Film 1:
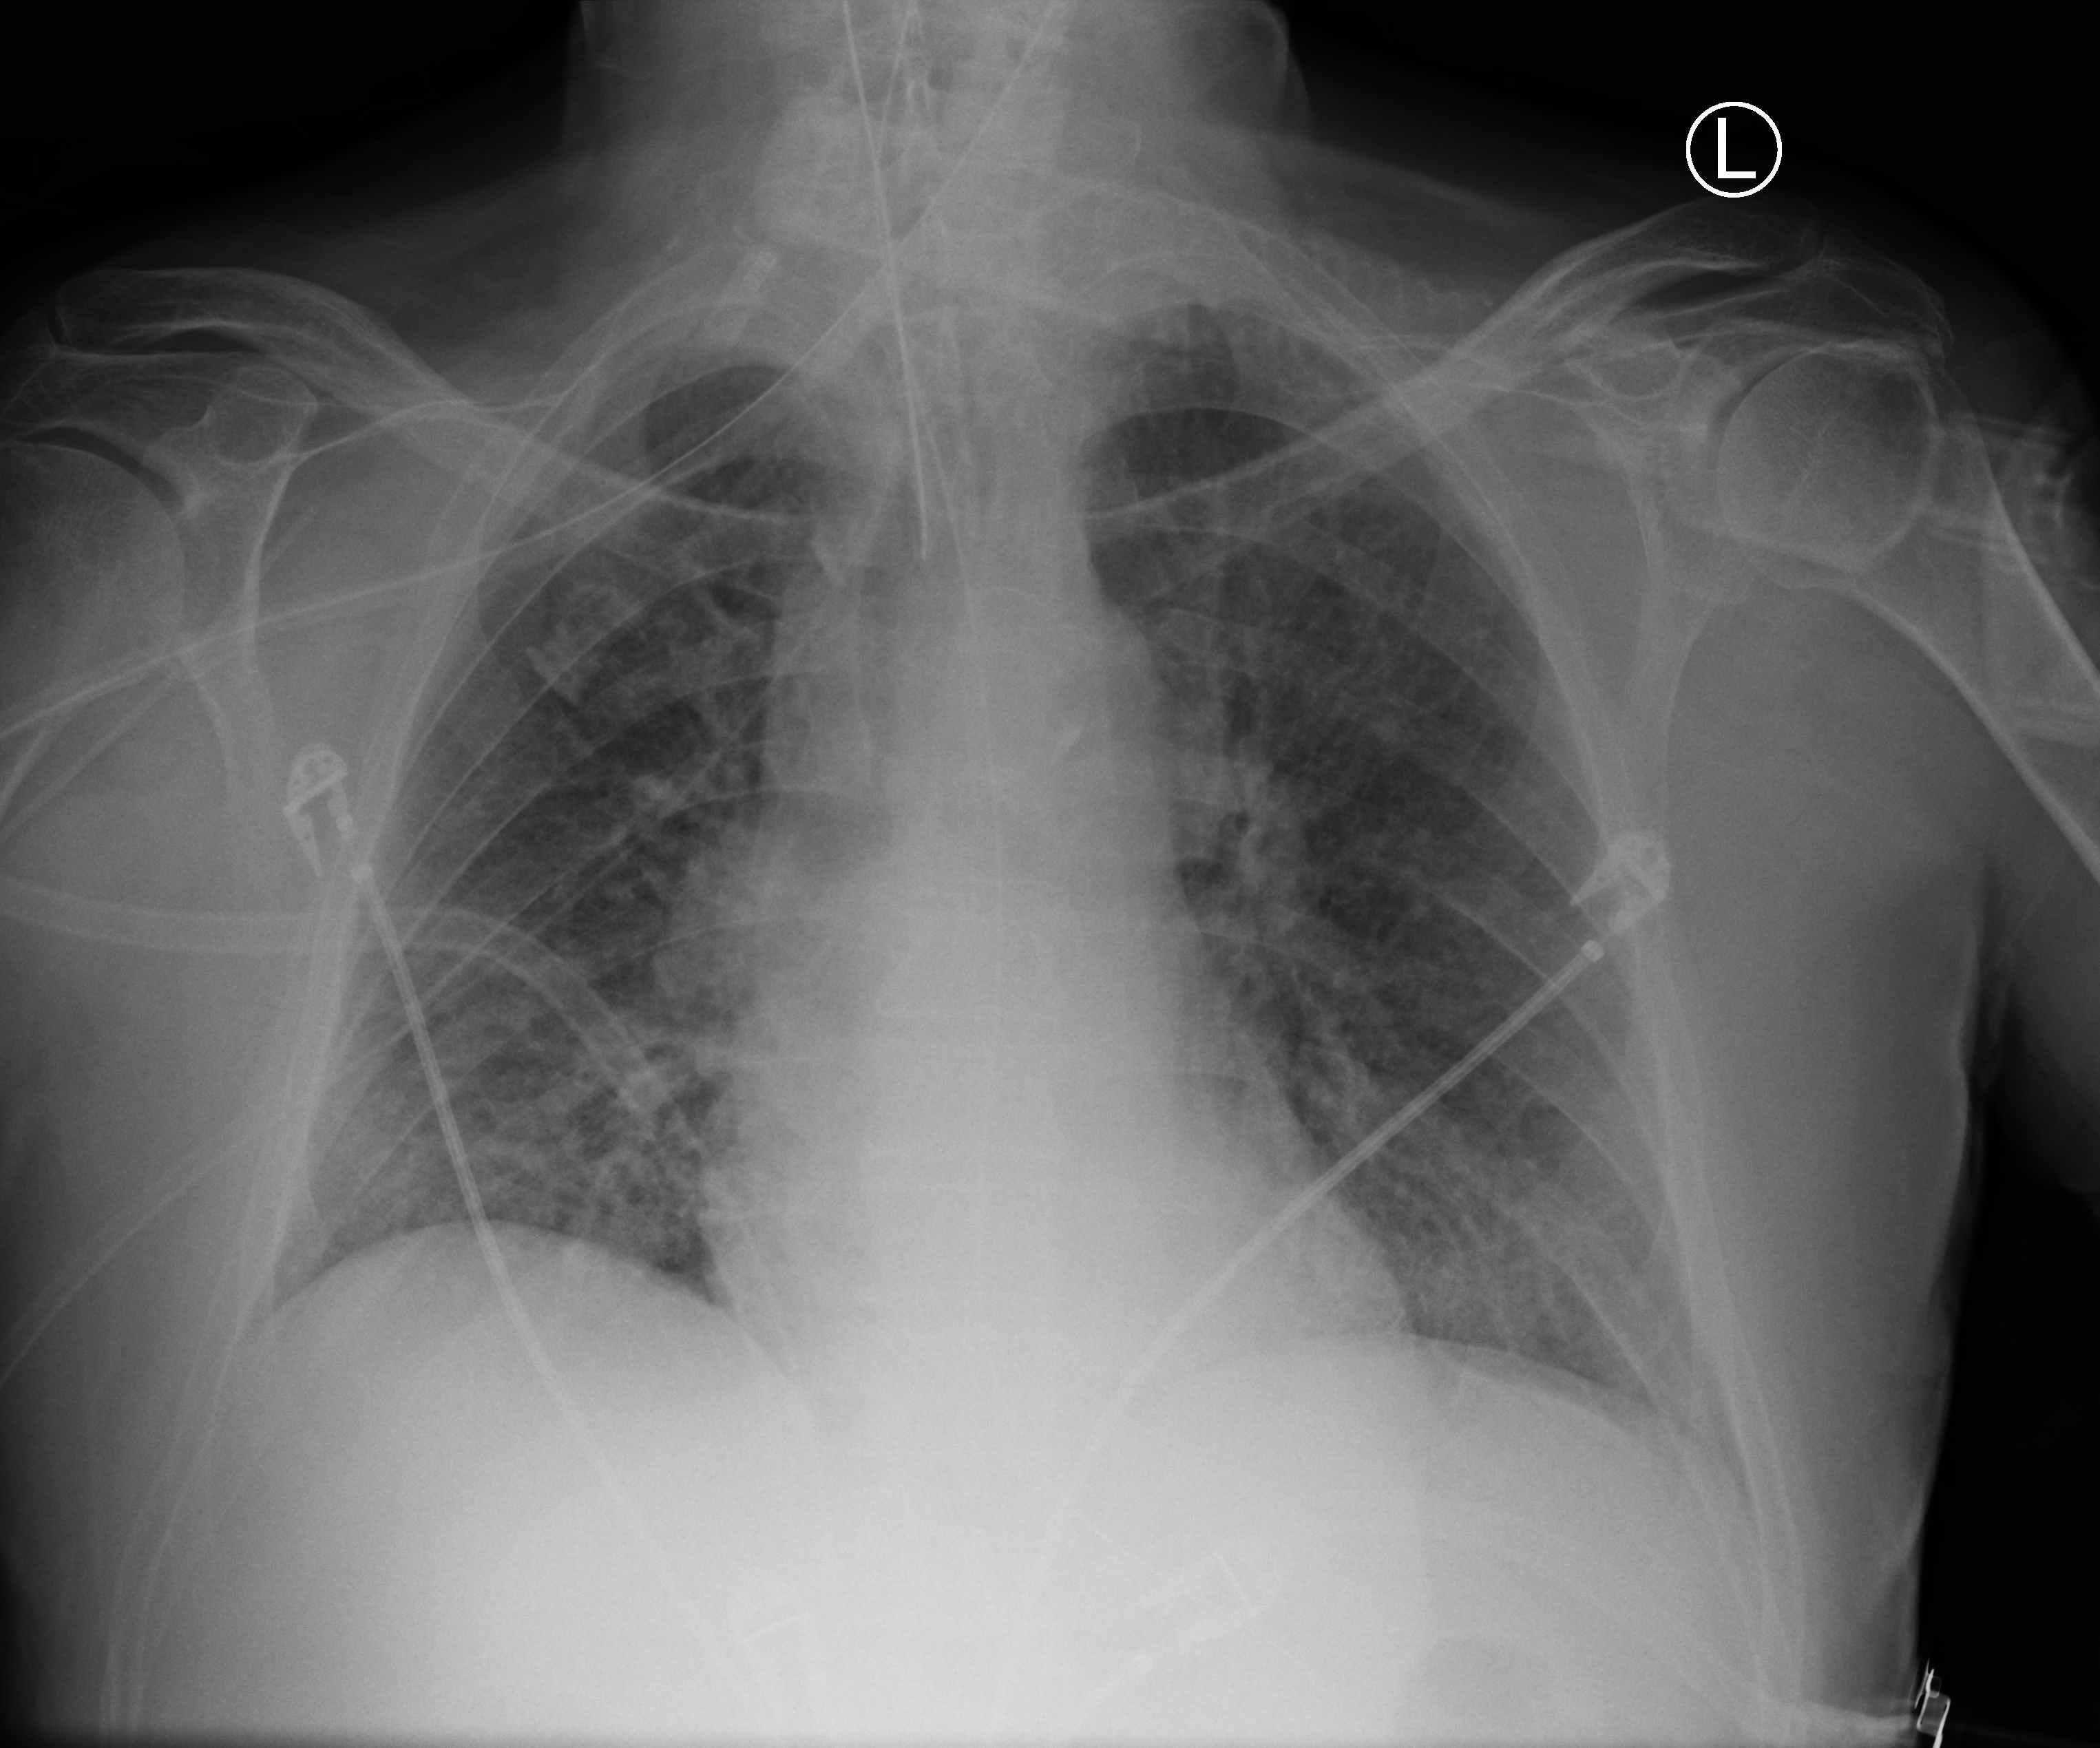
Frontal chest radiograph.
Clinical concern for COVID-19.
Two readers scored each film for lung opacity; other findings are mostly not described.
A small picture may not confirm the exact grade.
Right lung: one reader saw ground-glass opacity, involving 25–50%; the other saw mixed opacity, mostly ground-glass, involving 25–50%. Left lung: one reader saw ground-glass opacity, involving under 25%; the other saw mixed opacity, mostly ground-glass, involving 25–50%.
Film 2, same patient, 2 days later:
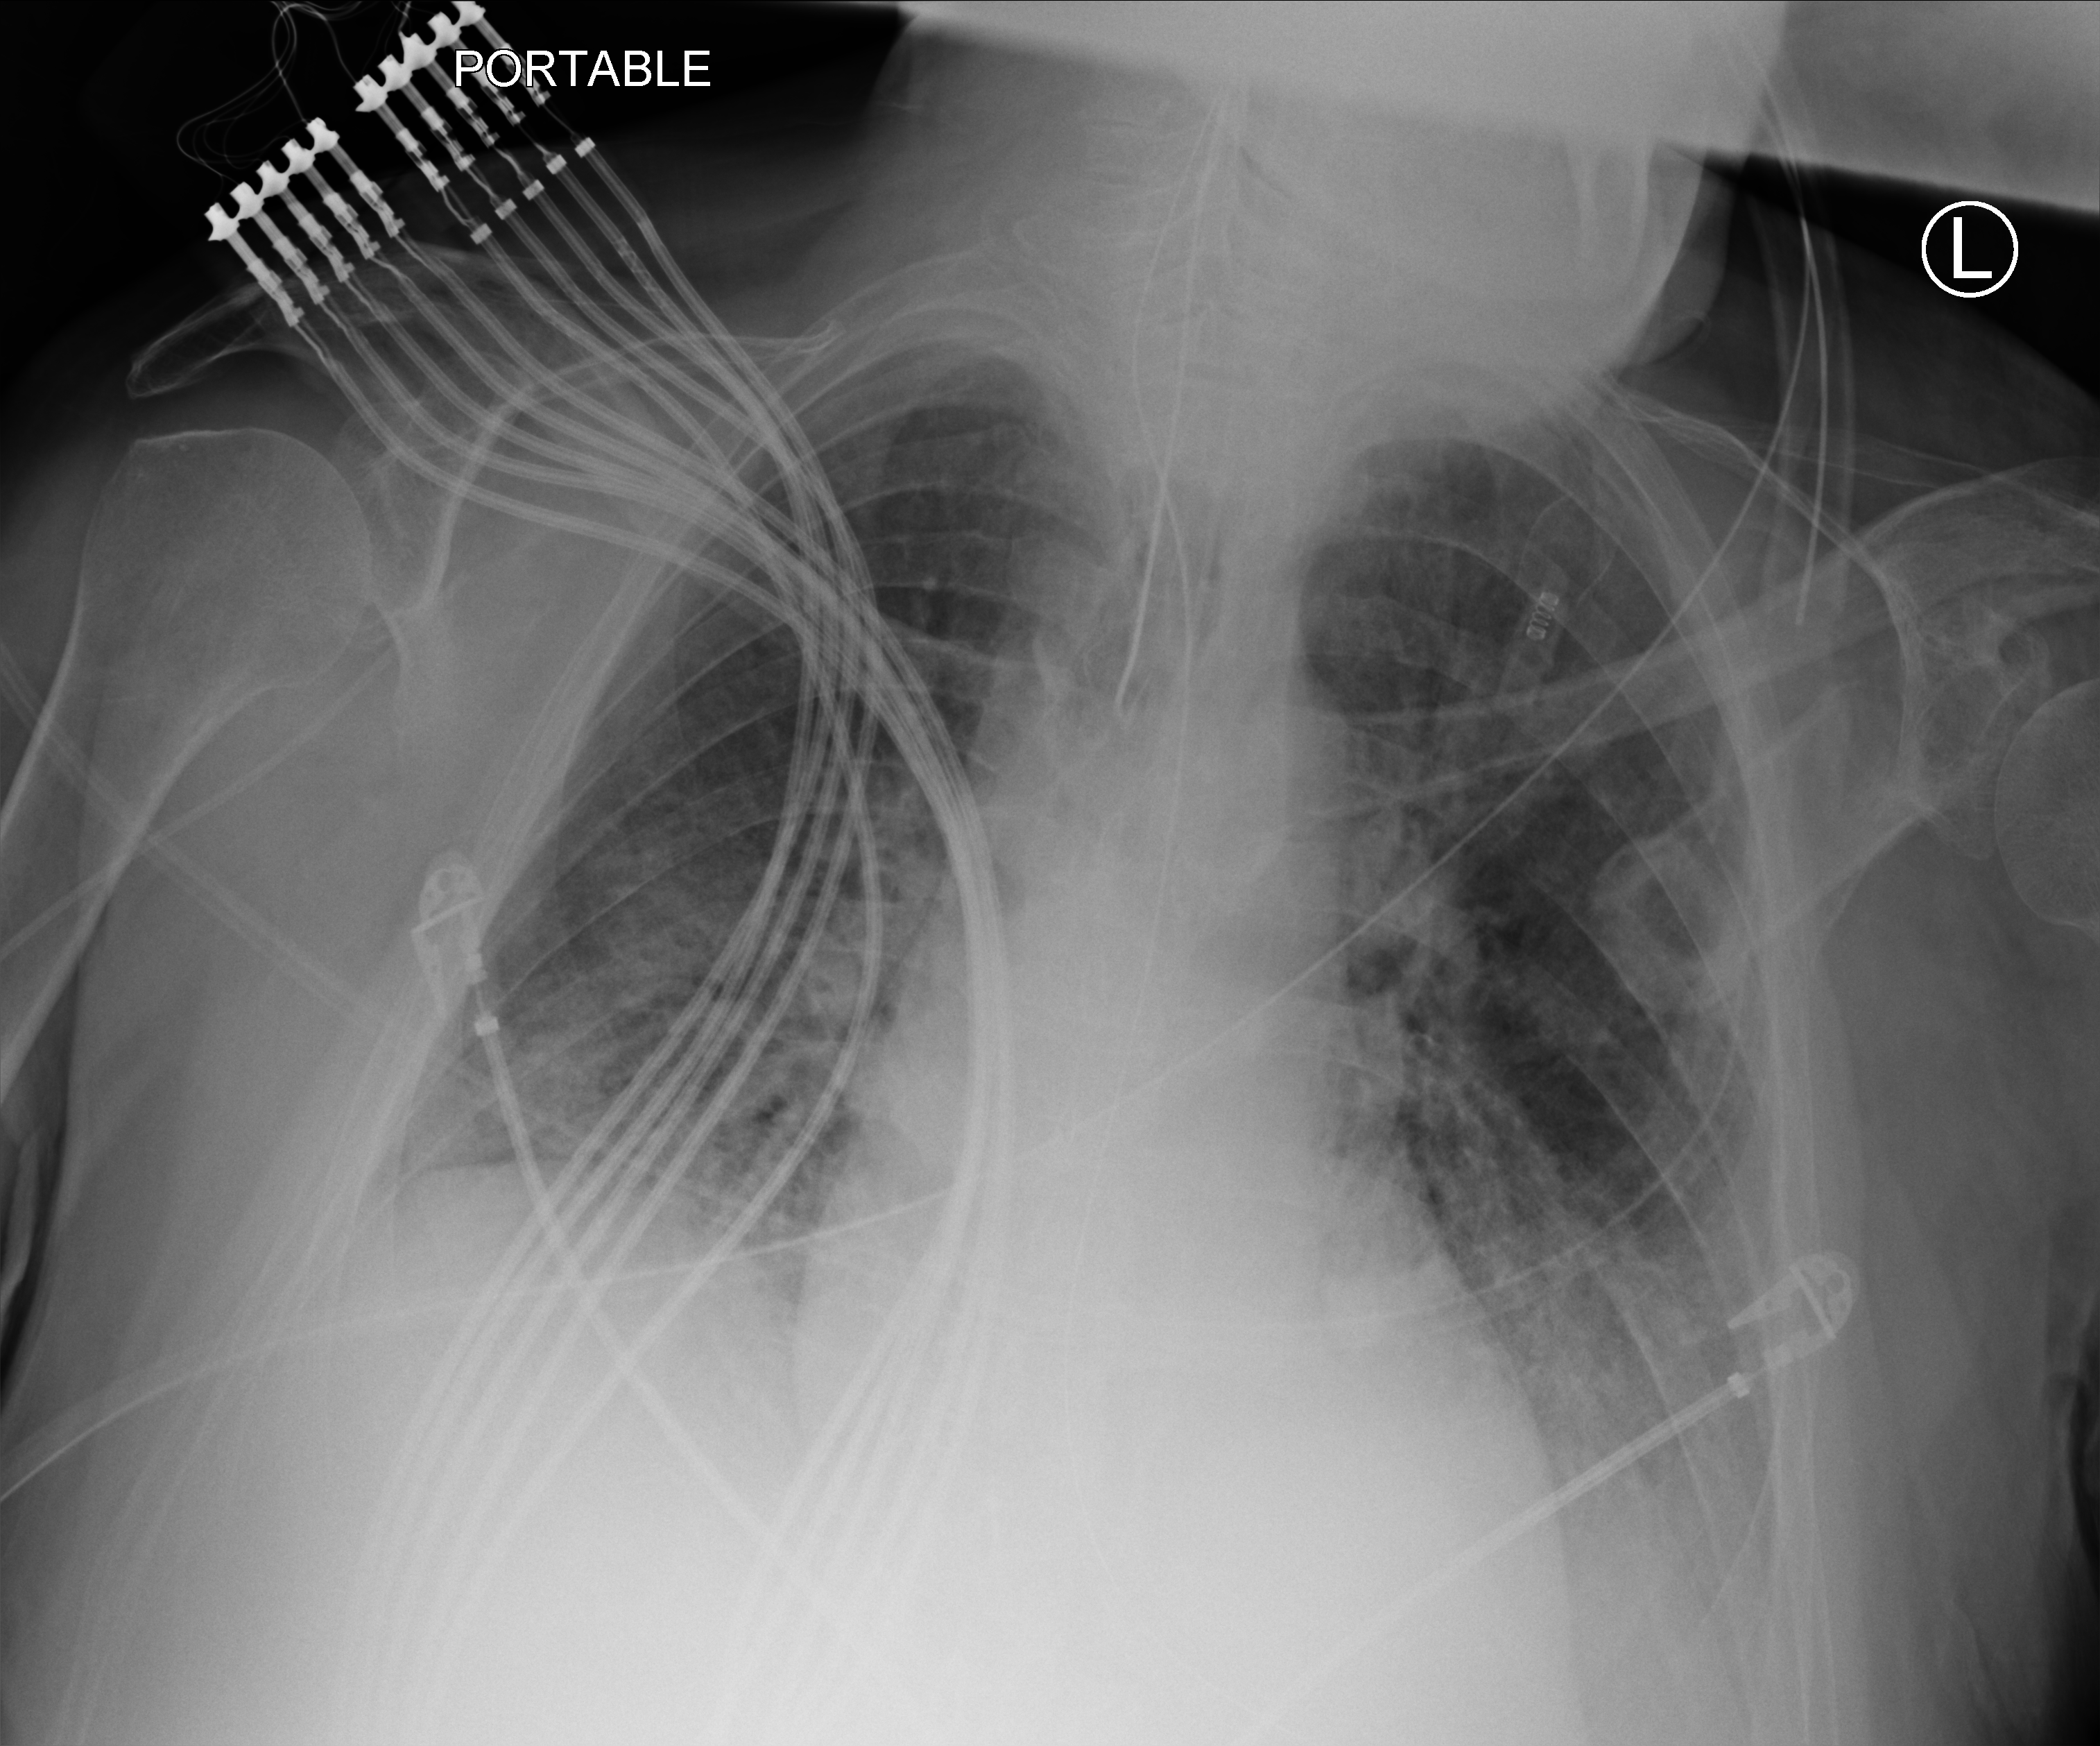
Right lung: one reader saw ground-glass opacity, involving 25–50%; the other saw mixed opacity, mostly ground-glass, involving 25–50%. Left lung: mixed opacity, mostly ground-glass, involving up to 50% (readers differ).
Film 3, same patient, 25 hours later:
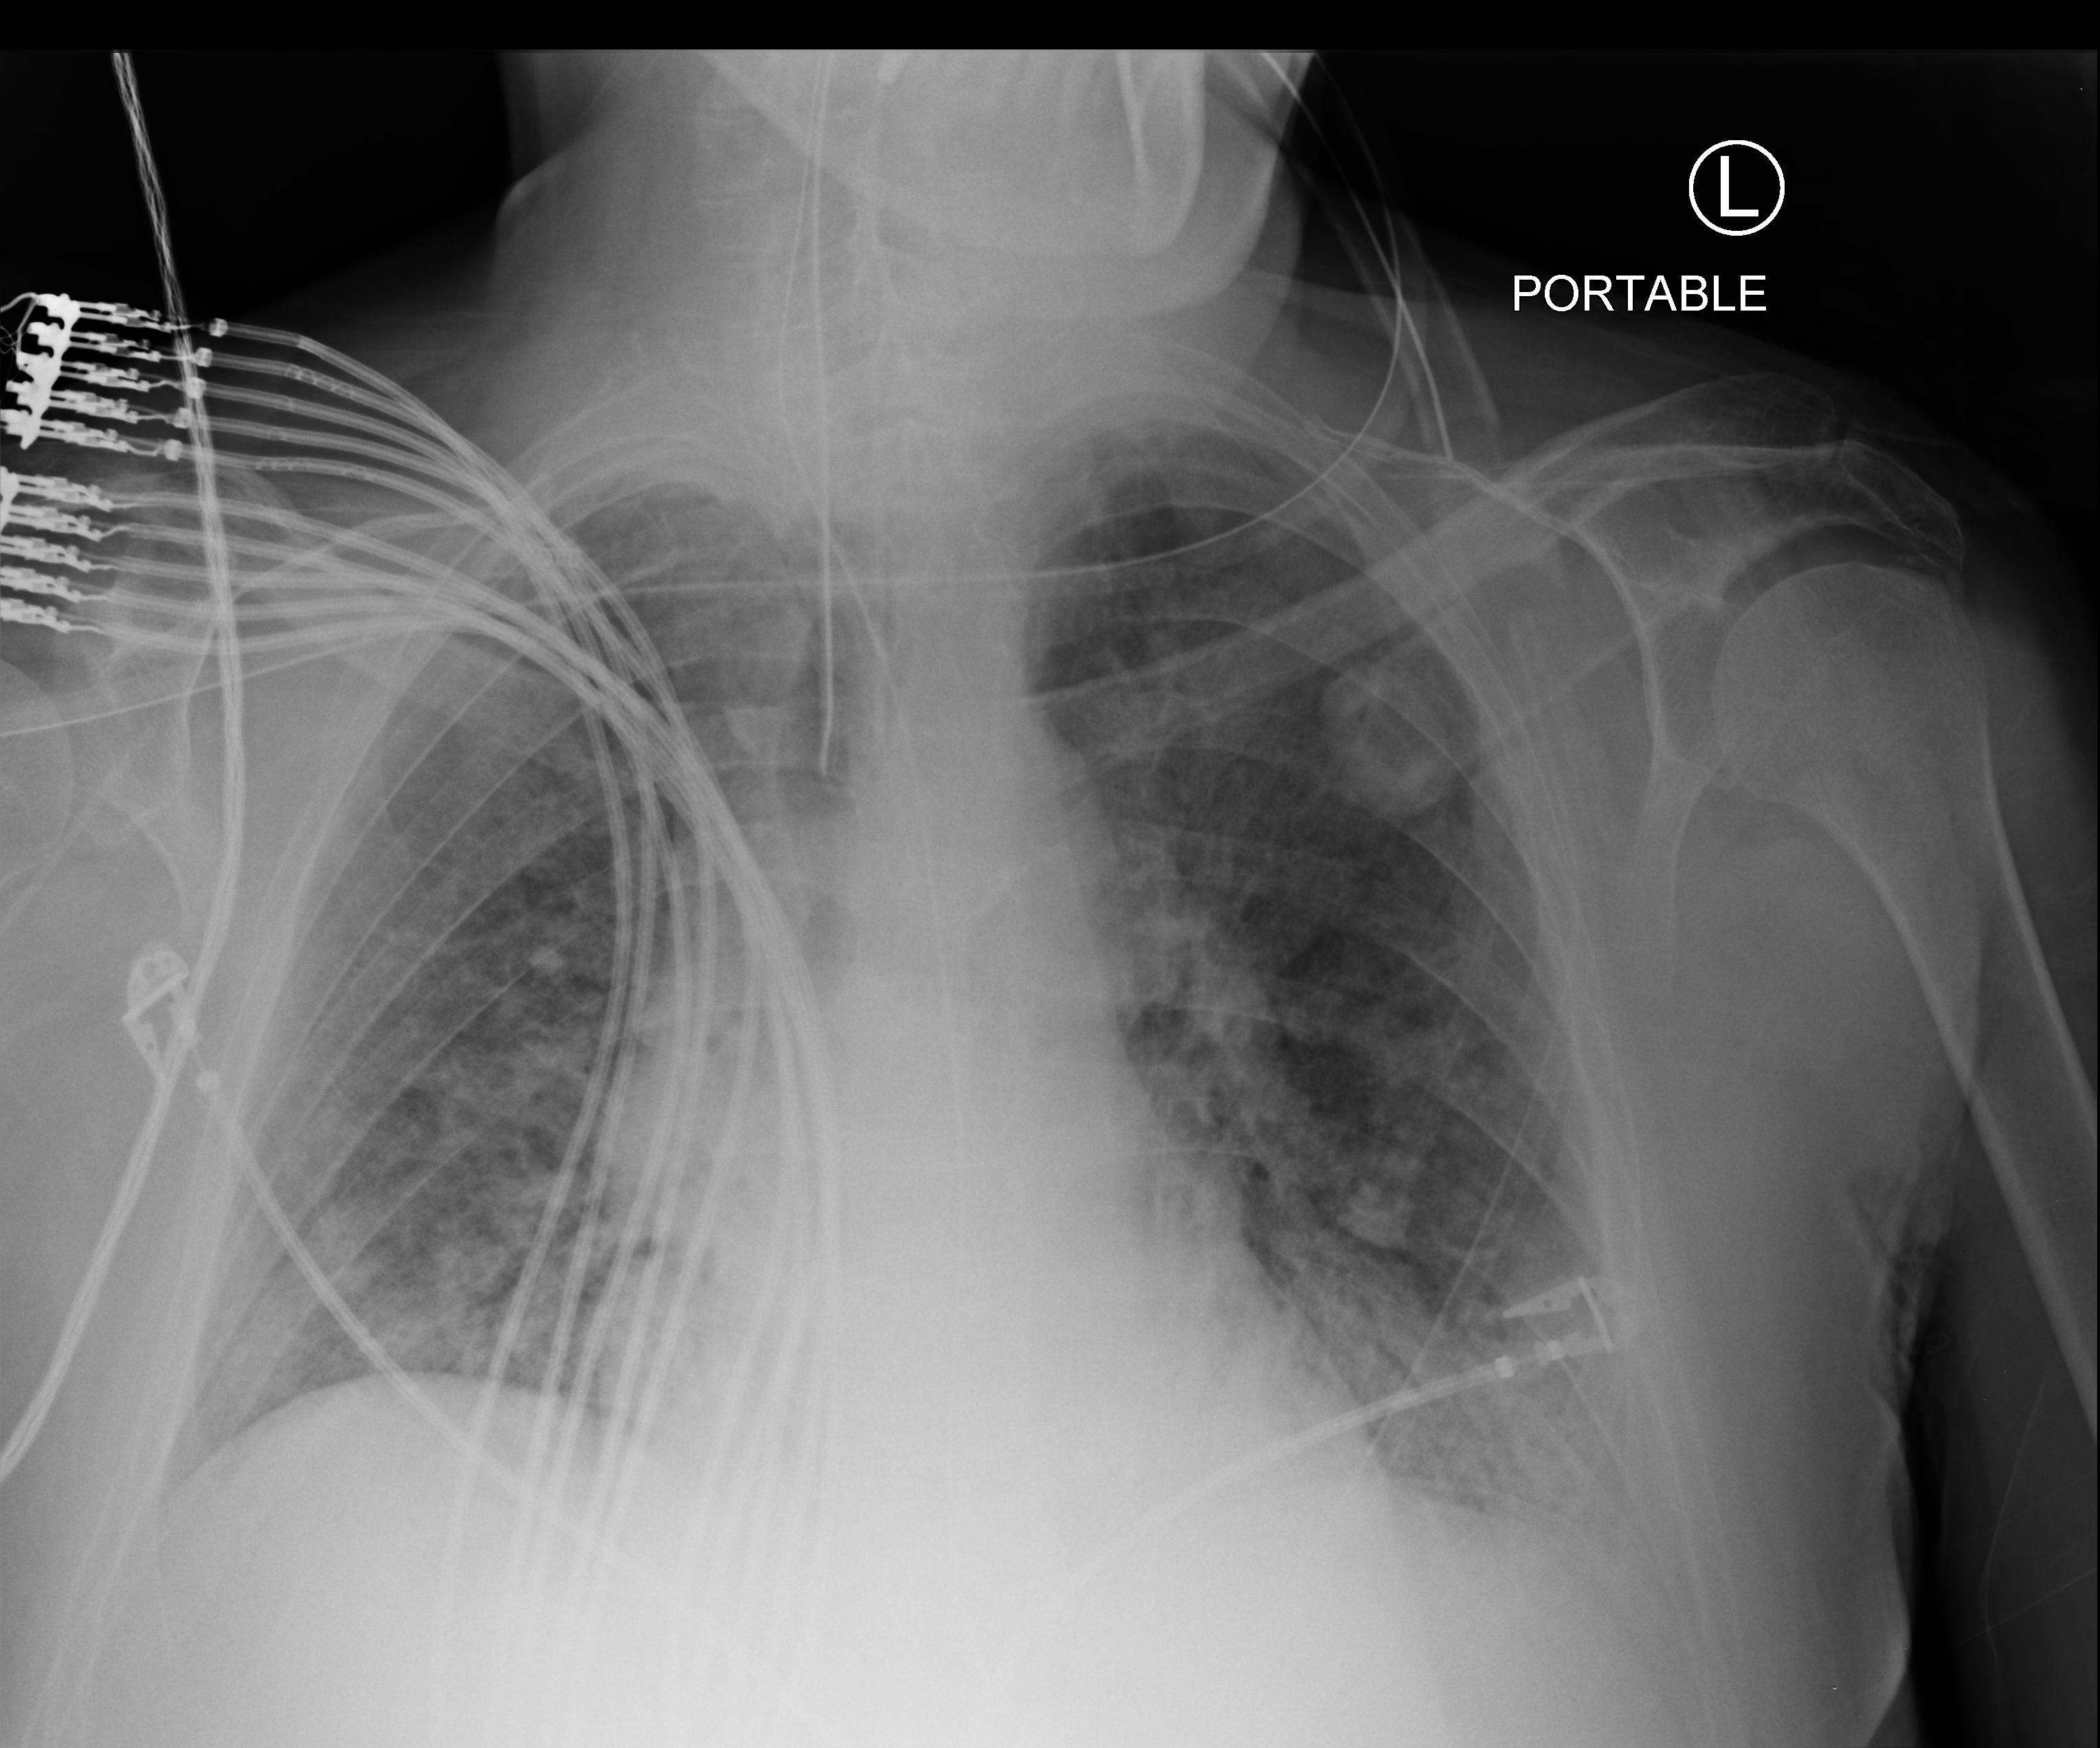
Right lung: one reader saw mixed opacity, mostly ground-glass, involving 25–50%; the other saw mixed opacity, mostly consolidation, involving 25–50%. Left lung: one reader saw mixed opacity, mostly ground-glass, involving 25–50%; the other saw mixed opacity, mostly consolidation, involving 25–50%.
Mean total extent rose from 3.5 of 8 on the first film to 4 on the last.